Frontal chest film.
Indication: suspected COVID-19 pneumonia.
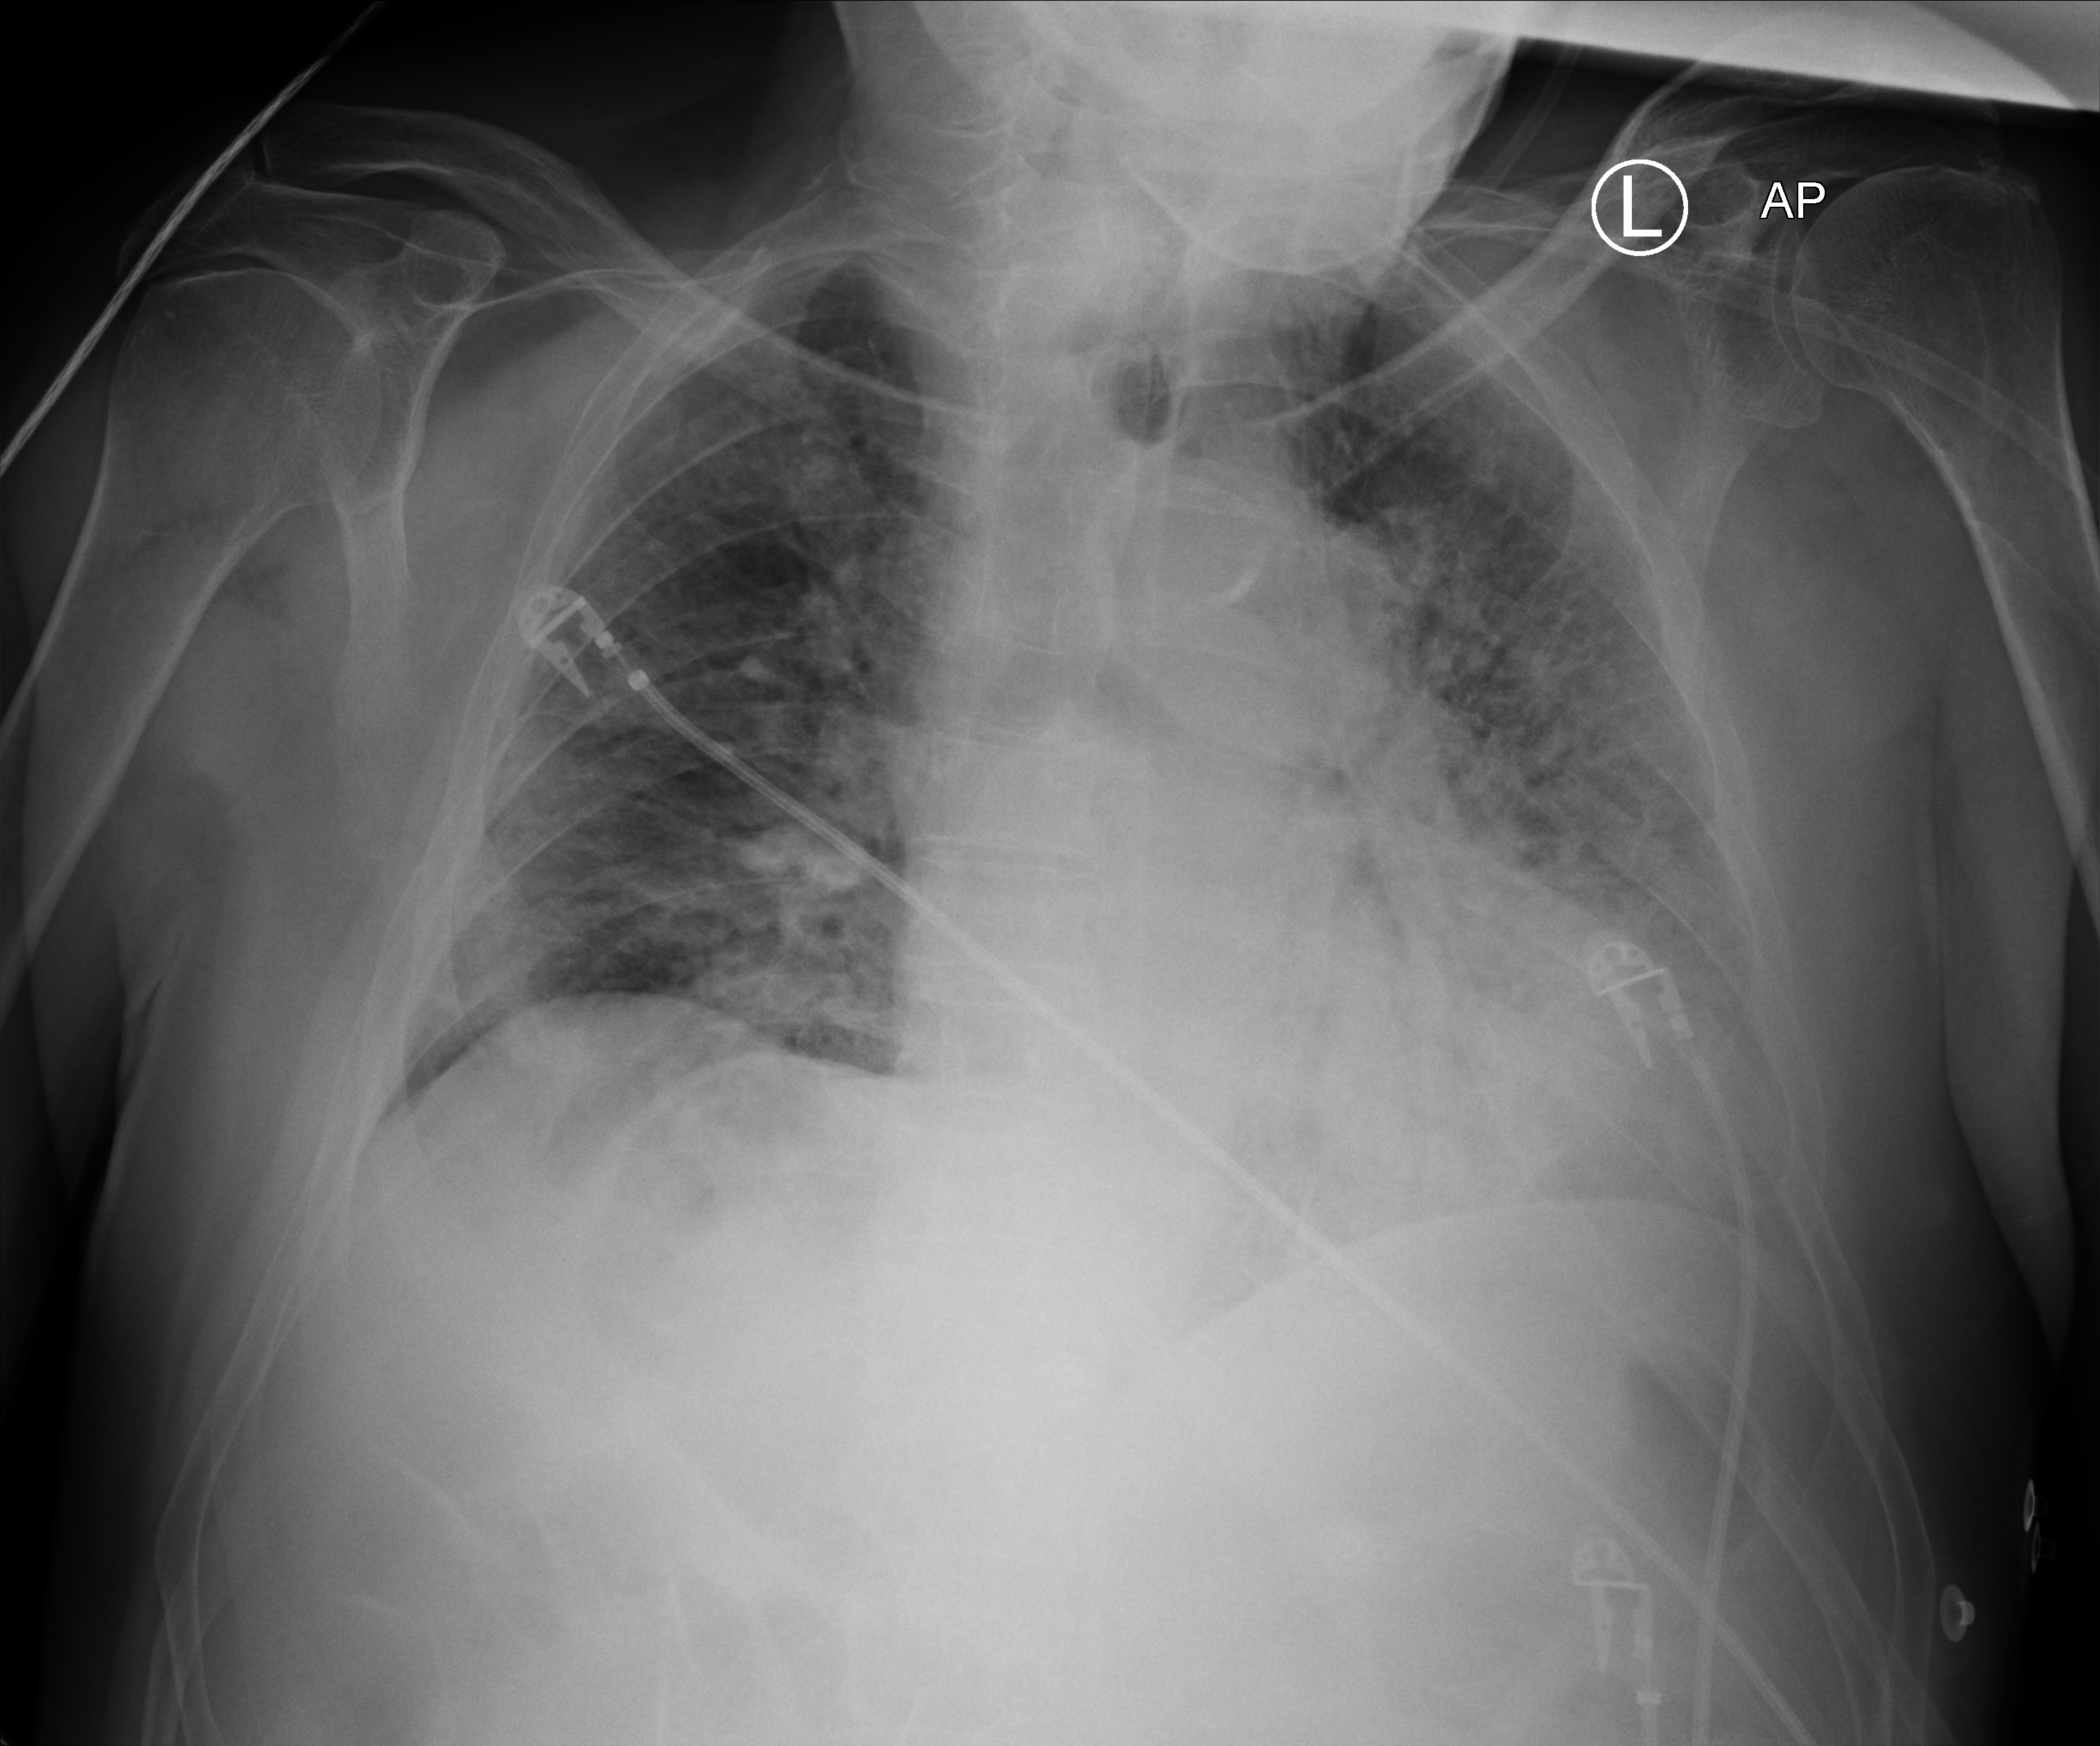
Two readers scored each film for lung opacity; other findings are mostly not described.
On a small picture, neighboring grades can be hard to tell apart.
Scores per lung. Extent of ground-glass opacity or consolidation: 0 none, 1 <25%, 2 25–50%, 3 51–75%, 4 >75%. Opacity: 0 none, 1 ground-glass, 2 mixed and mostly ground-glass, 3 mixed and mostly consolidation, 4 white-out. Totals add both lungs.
Reader 1: extent right 1, left 4 (total 5); opacity right 2, left 3 (total 5).
Reader 2: extent right 3, left 3 (total 6); opacity right 2, left 3 (total 5).